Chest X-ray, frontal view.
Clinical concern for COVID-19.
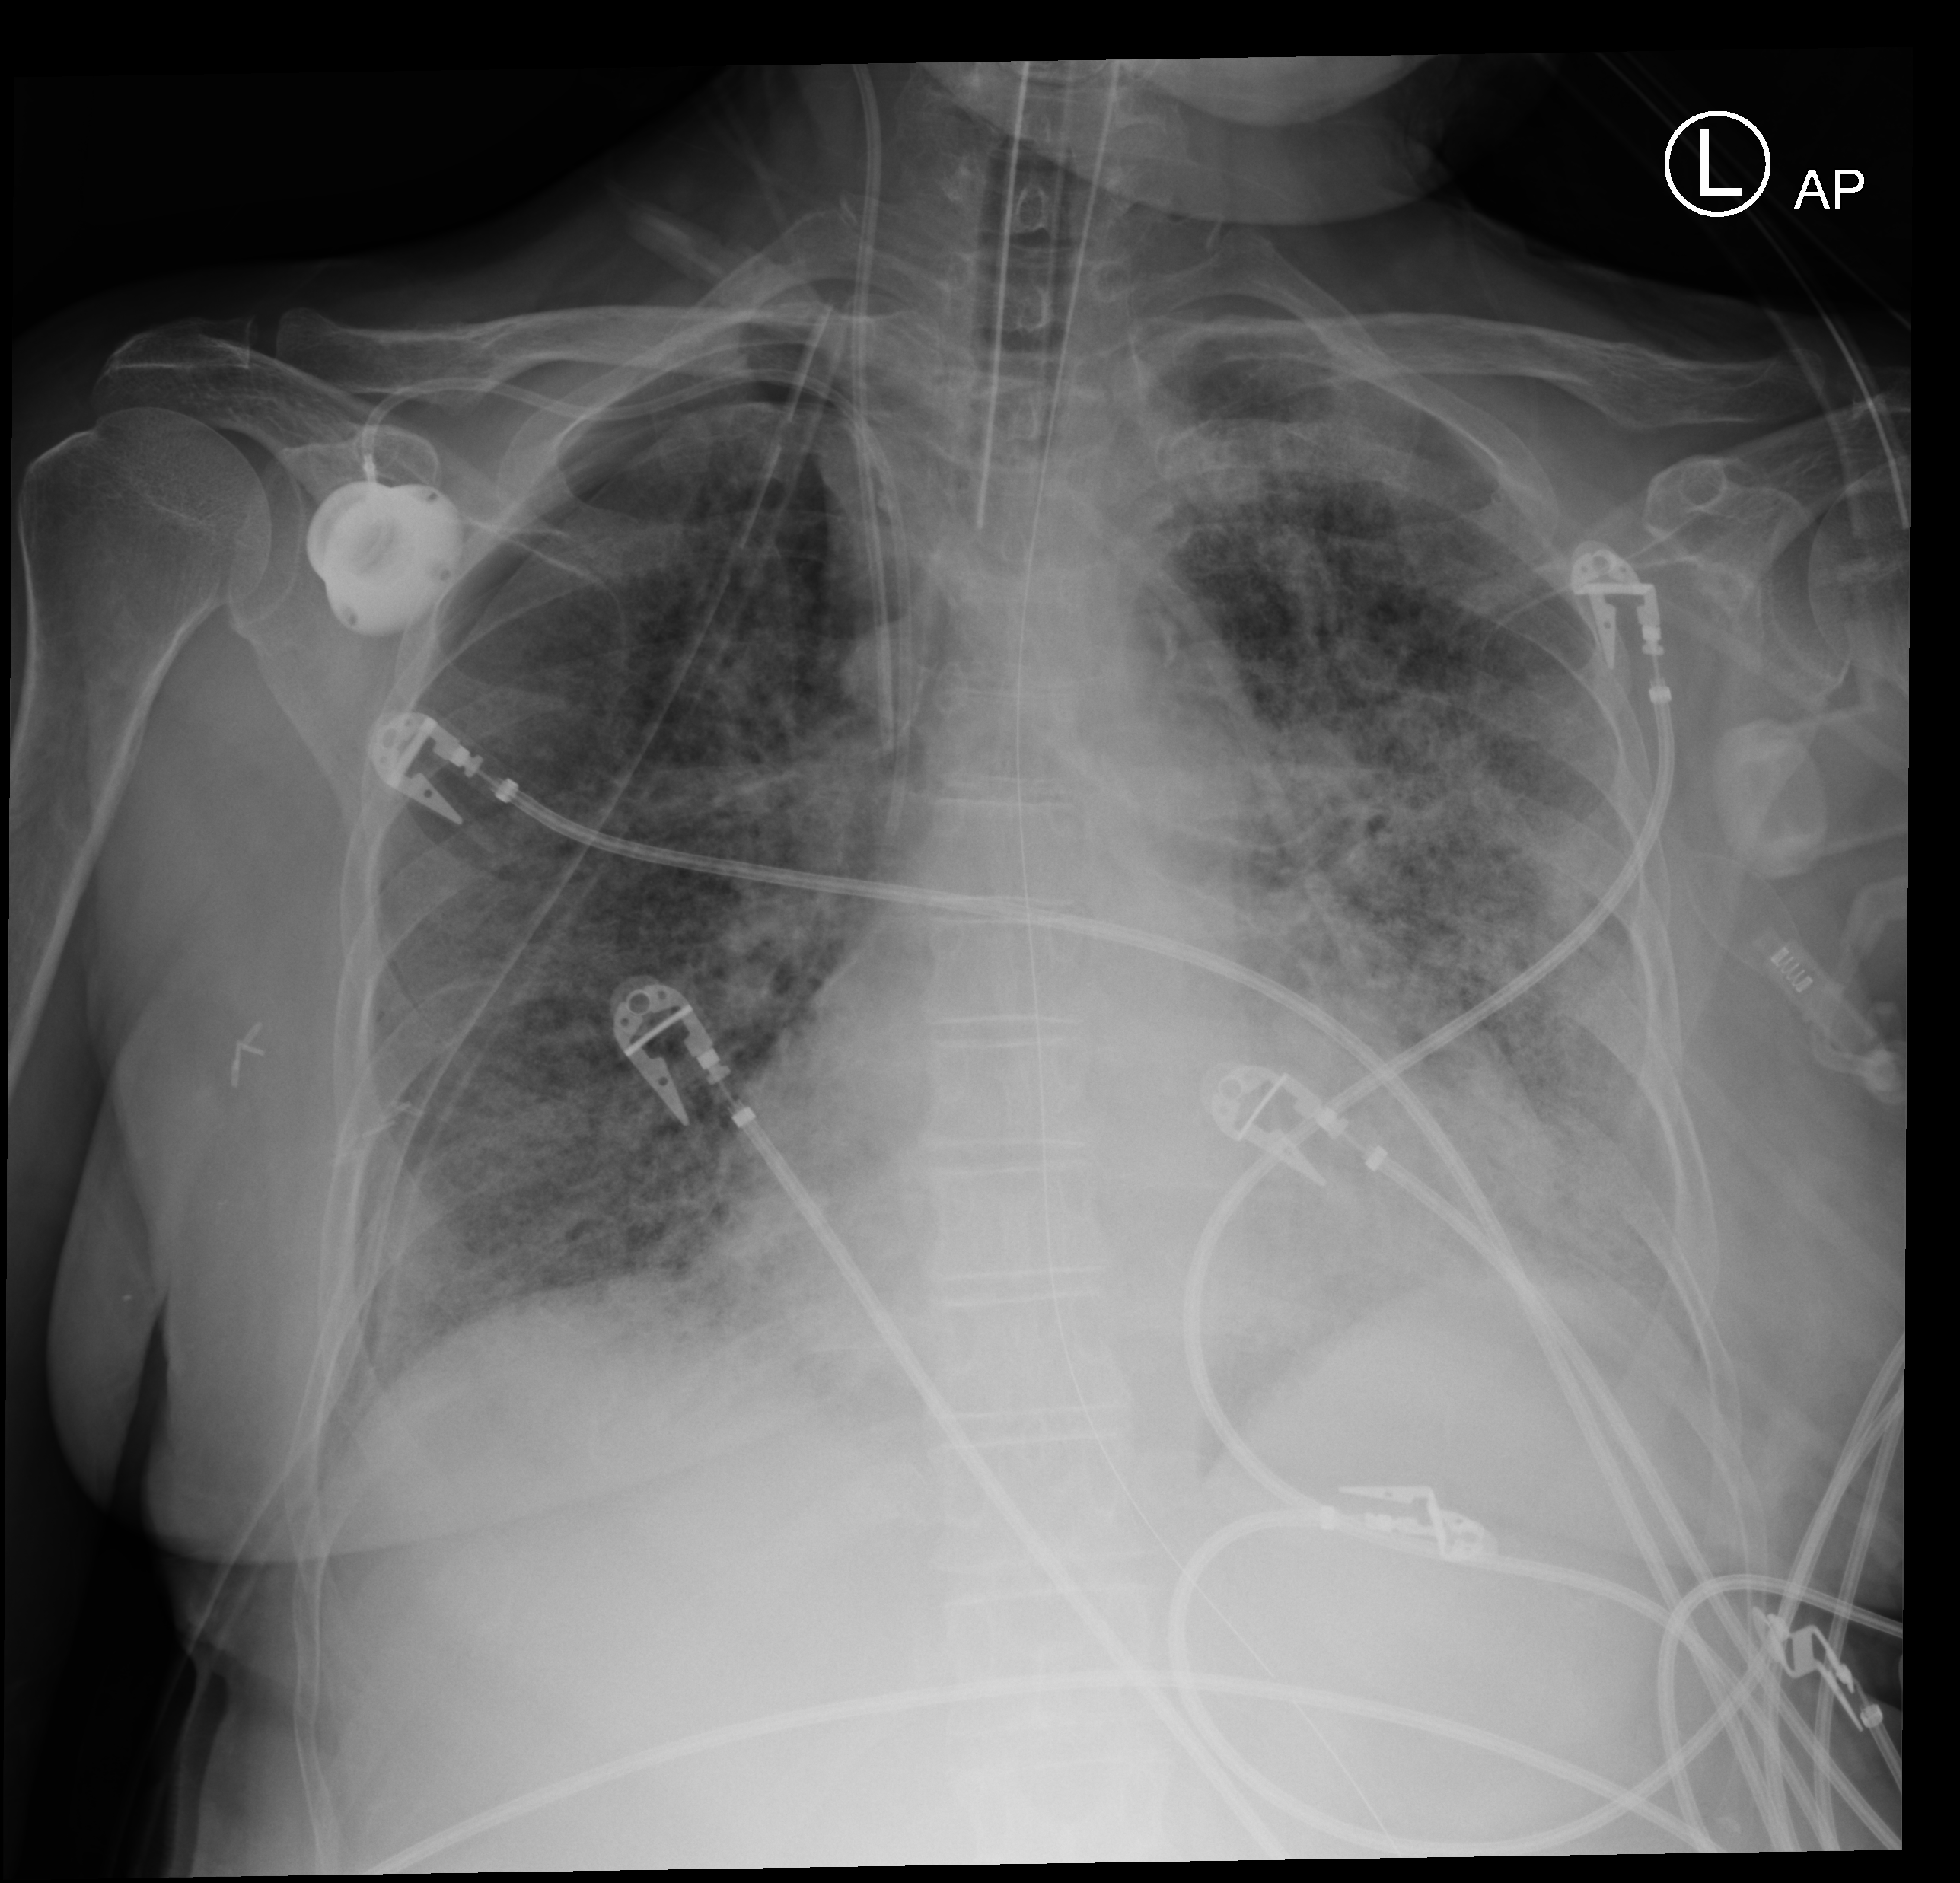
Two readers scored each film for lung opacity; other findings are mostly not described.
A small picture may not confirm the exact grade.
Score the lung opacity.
Right lung: mixed opacity, mostly ground-glass, involving 51–100% (readers differ). Left lung: mixed opacity, mostly consolidation, involving over 75%.